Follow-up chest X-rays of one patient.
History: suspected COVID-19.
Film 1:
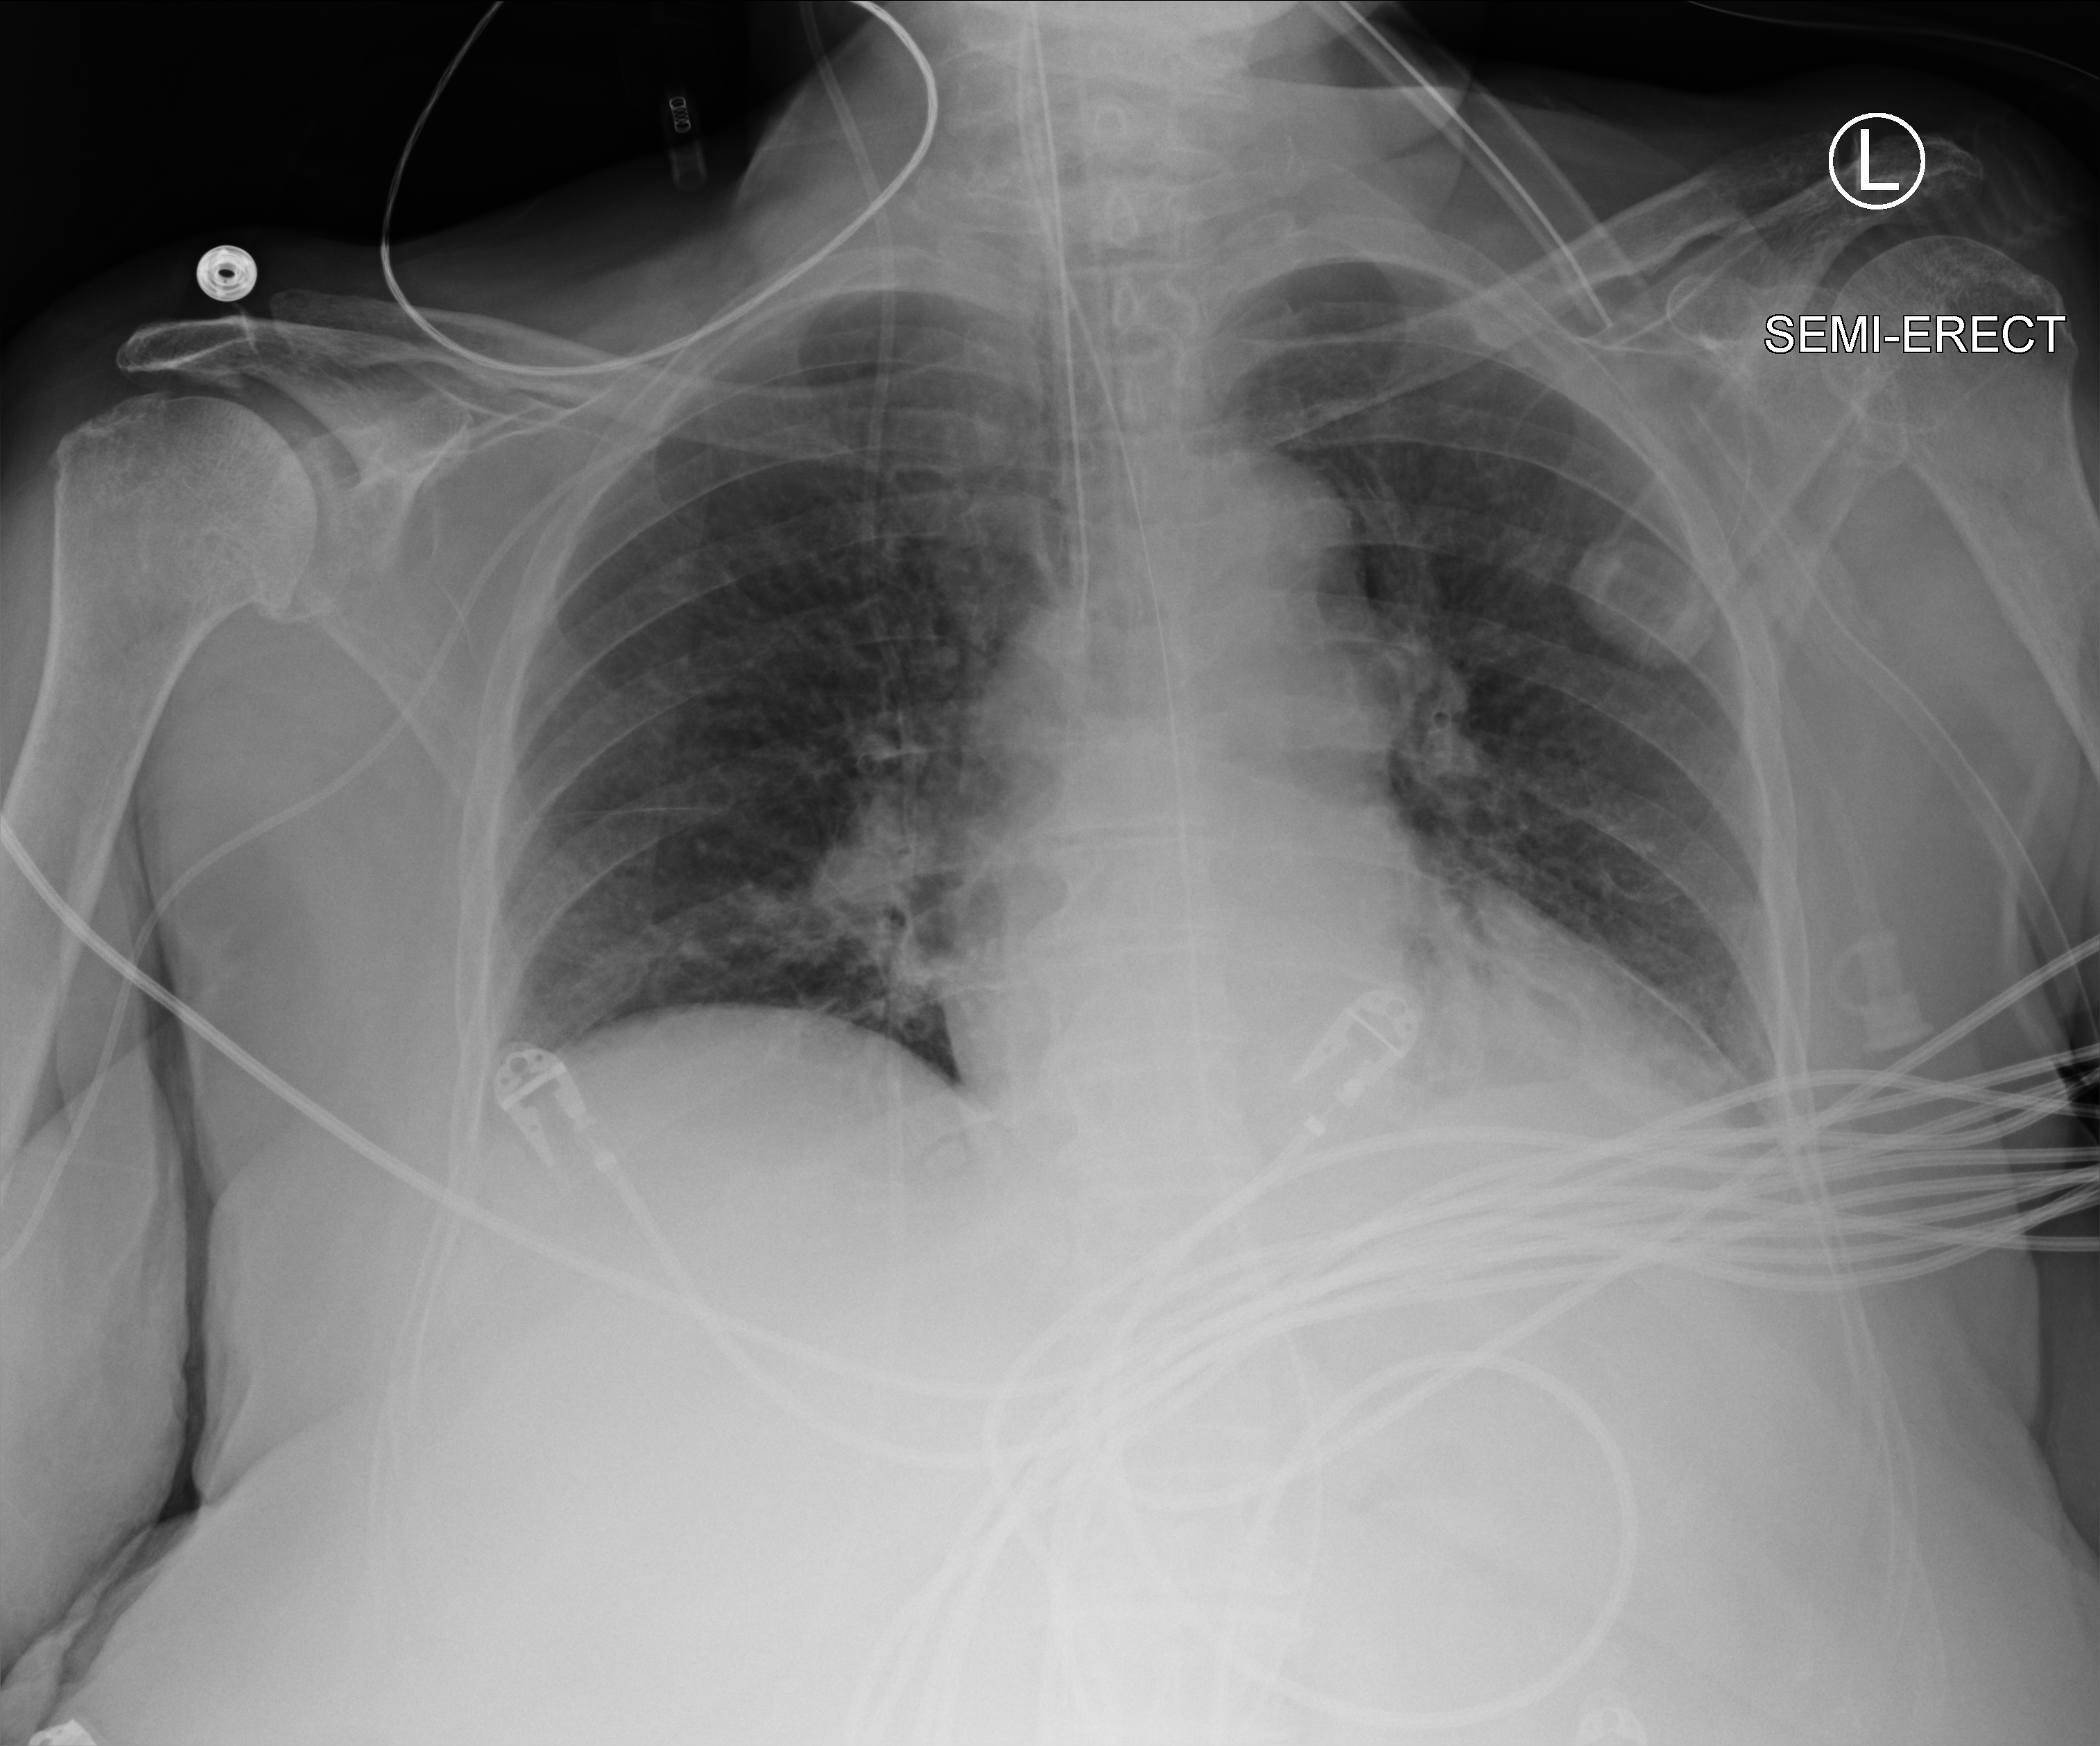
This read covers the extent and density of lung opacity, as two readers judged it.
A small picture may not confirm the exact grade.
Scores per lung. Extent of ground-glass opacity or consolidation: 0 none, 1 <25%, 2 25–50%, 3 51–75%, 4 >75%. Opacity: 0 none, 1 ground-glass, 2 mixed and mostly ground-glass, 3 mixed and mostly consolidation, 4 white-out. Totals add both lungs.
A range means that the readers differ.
Right lung extent 0, opacity 0; left lung extent 1, opacity 2–3. Mean totals: extent 1 of 8, opacity 2.5 of 8.
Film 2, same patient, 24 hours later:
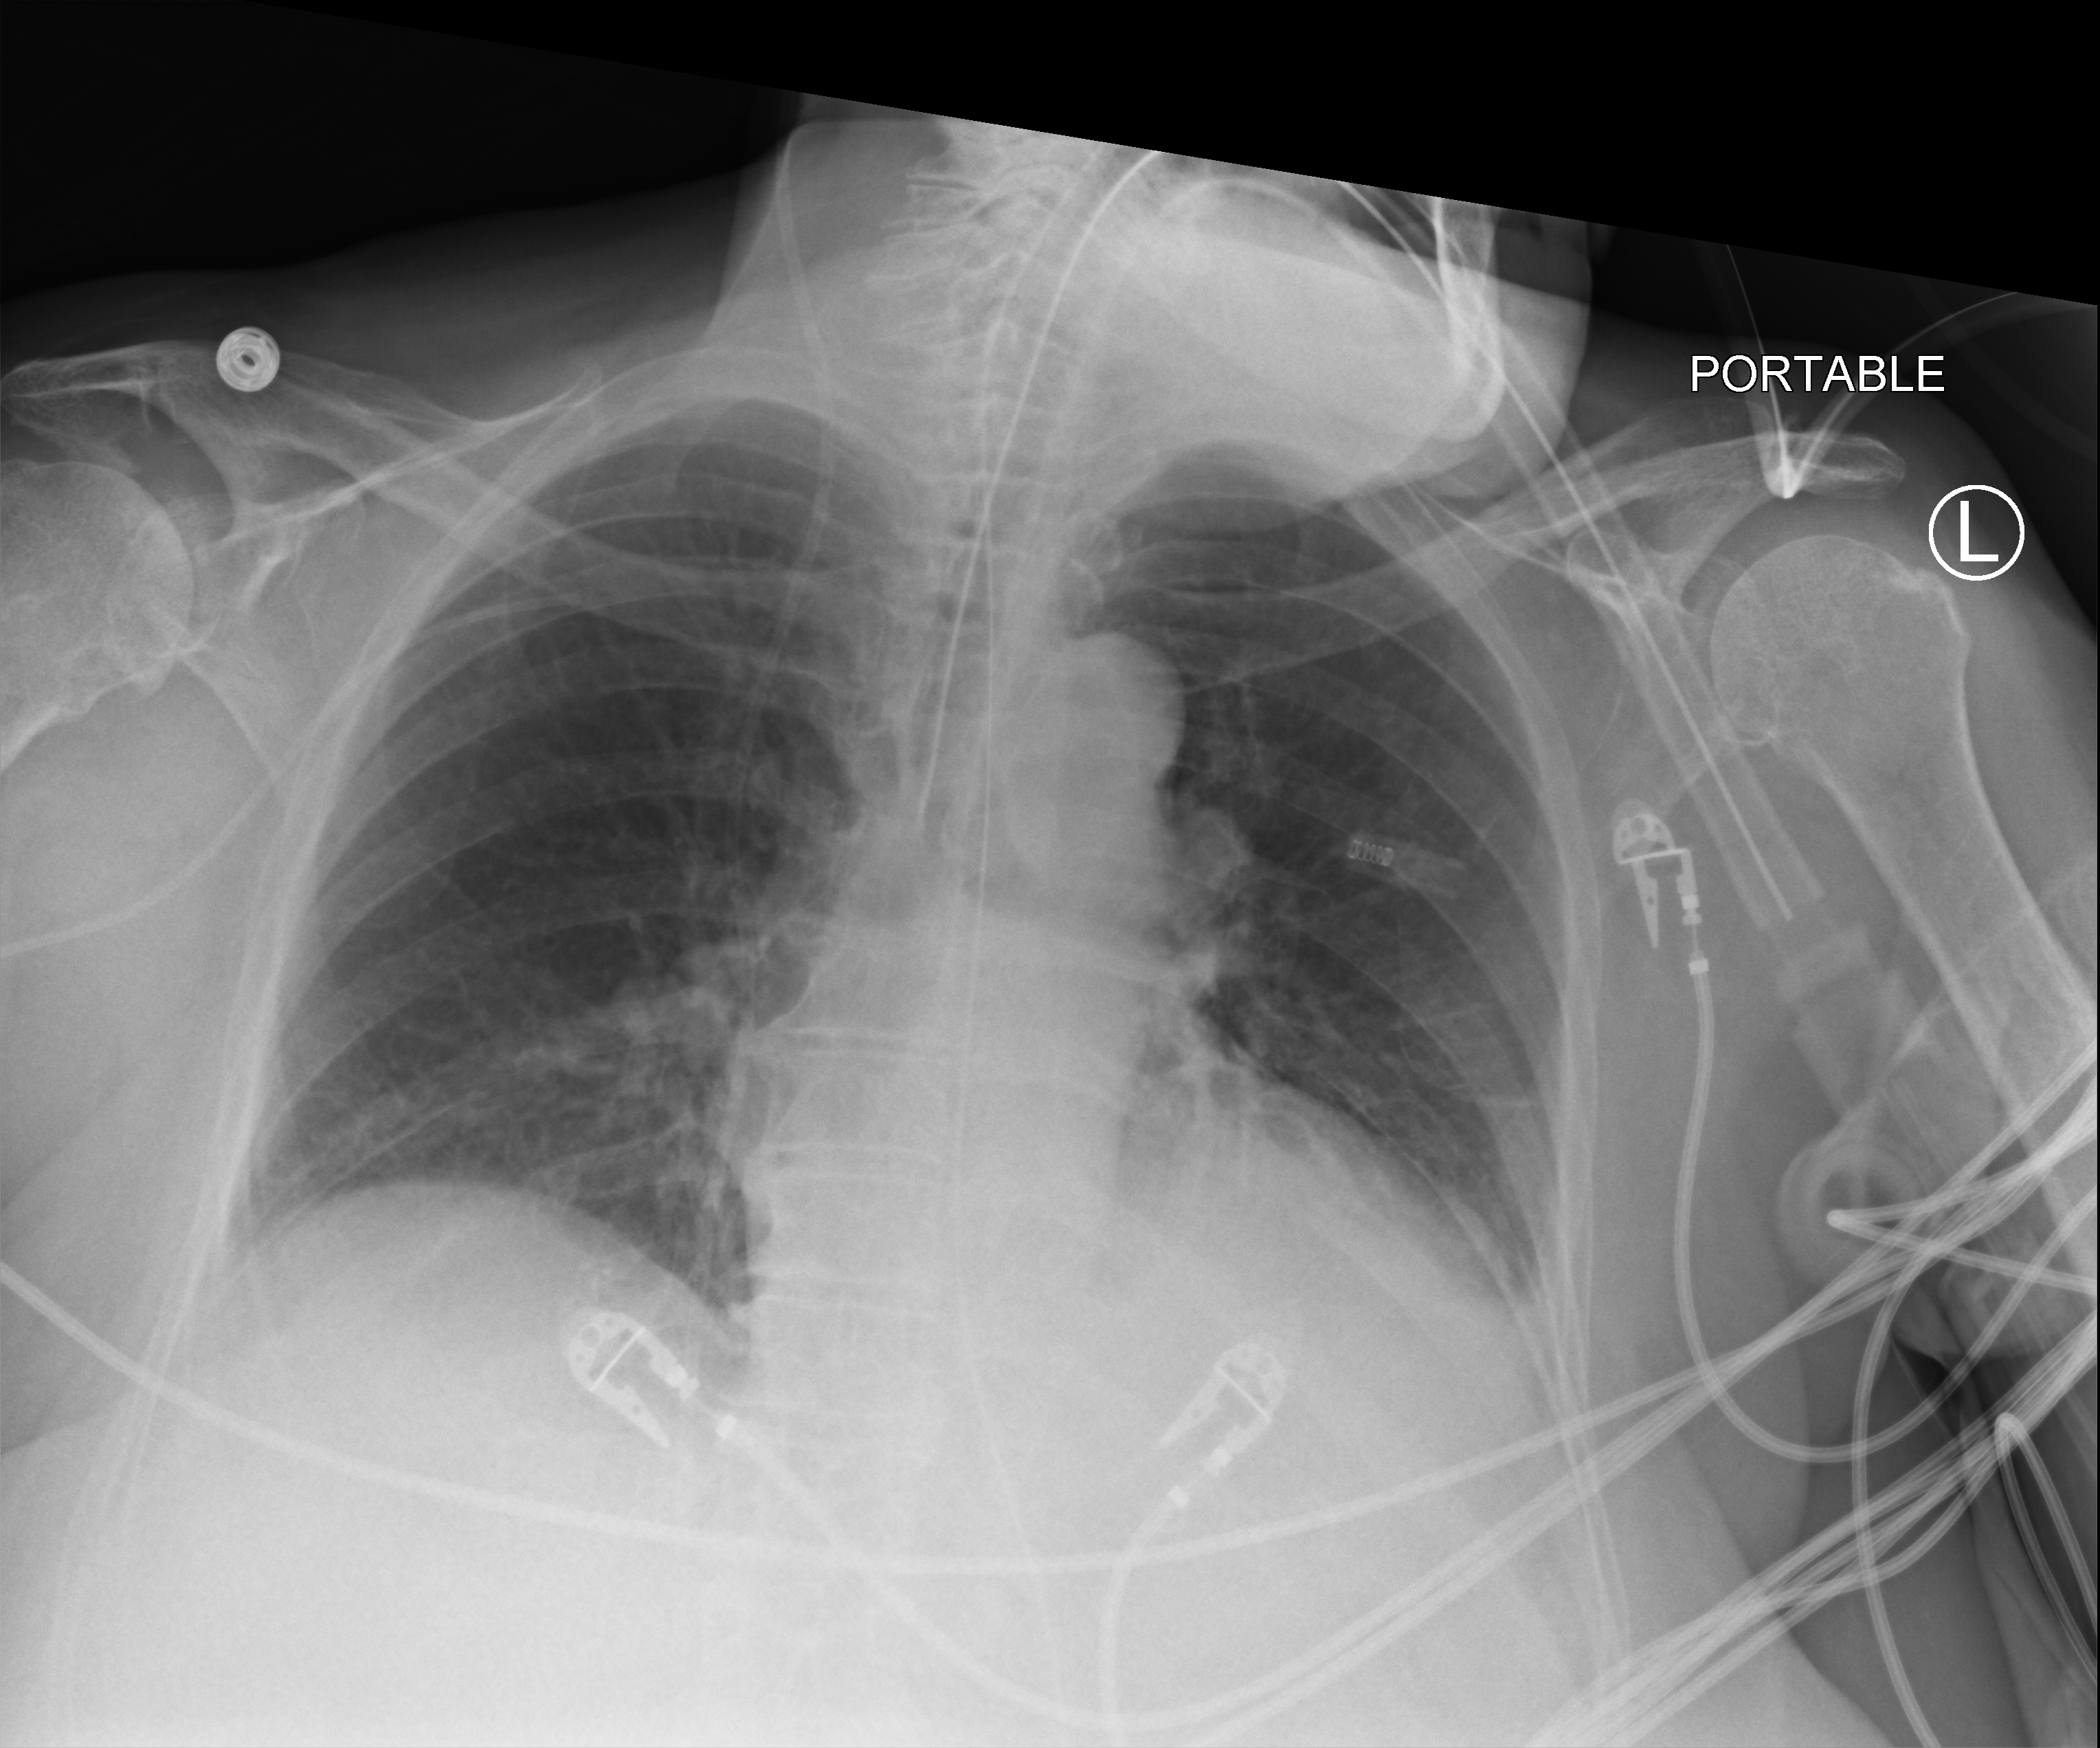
Right lung extent 0–1, opacity 0–1; left lung extent 1, opacity 2–3. Mean totals: extent 1.5 of 8, opacity 3 of 8.
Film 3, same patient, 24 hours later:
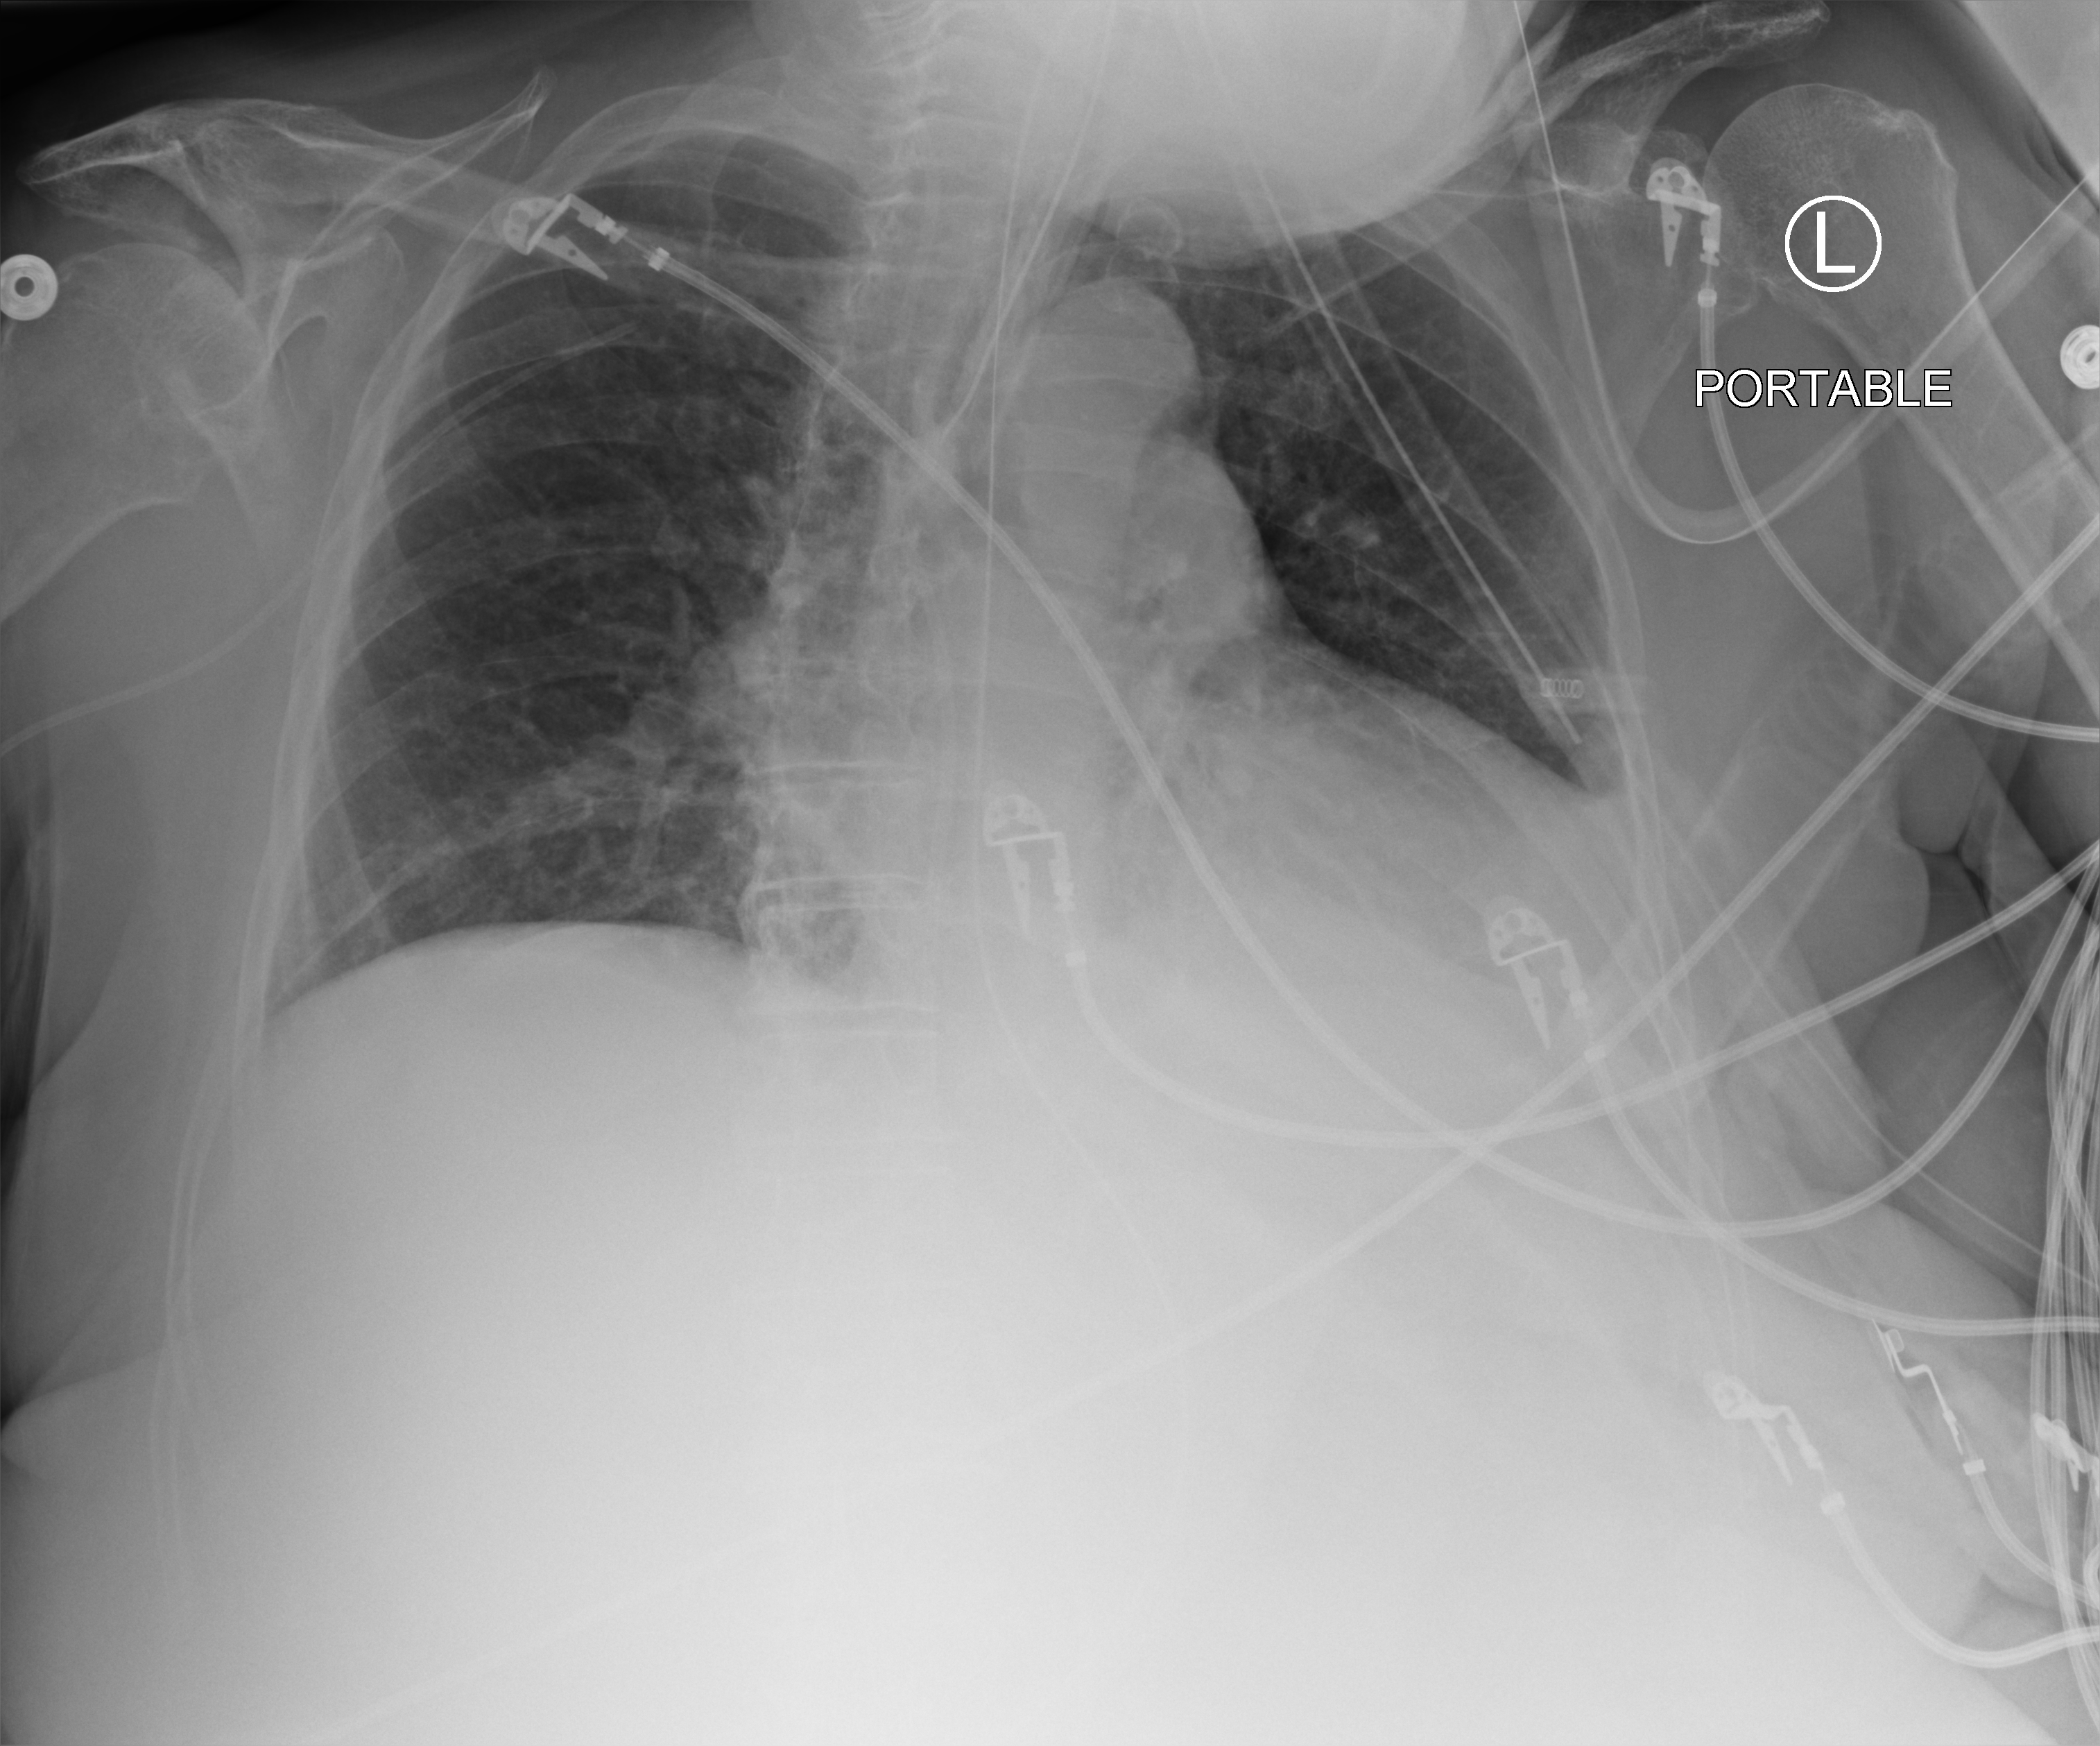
Right lung extent 0–1, opacity 0–1; left lung extent 1, opacity 2–3. Mean totals: extent 1.5 of 8, opacity 3 of 8.
From the first film to the last, mean total extent rose from 1 to 1.5 of 8.